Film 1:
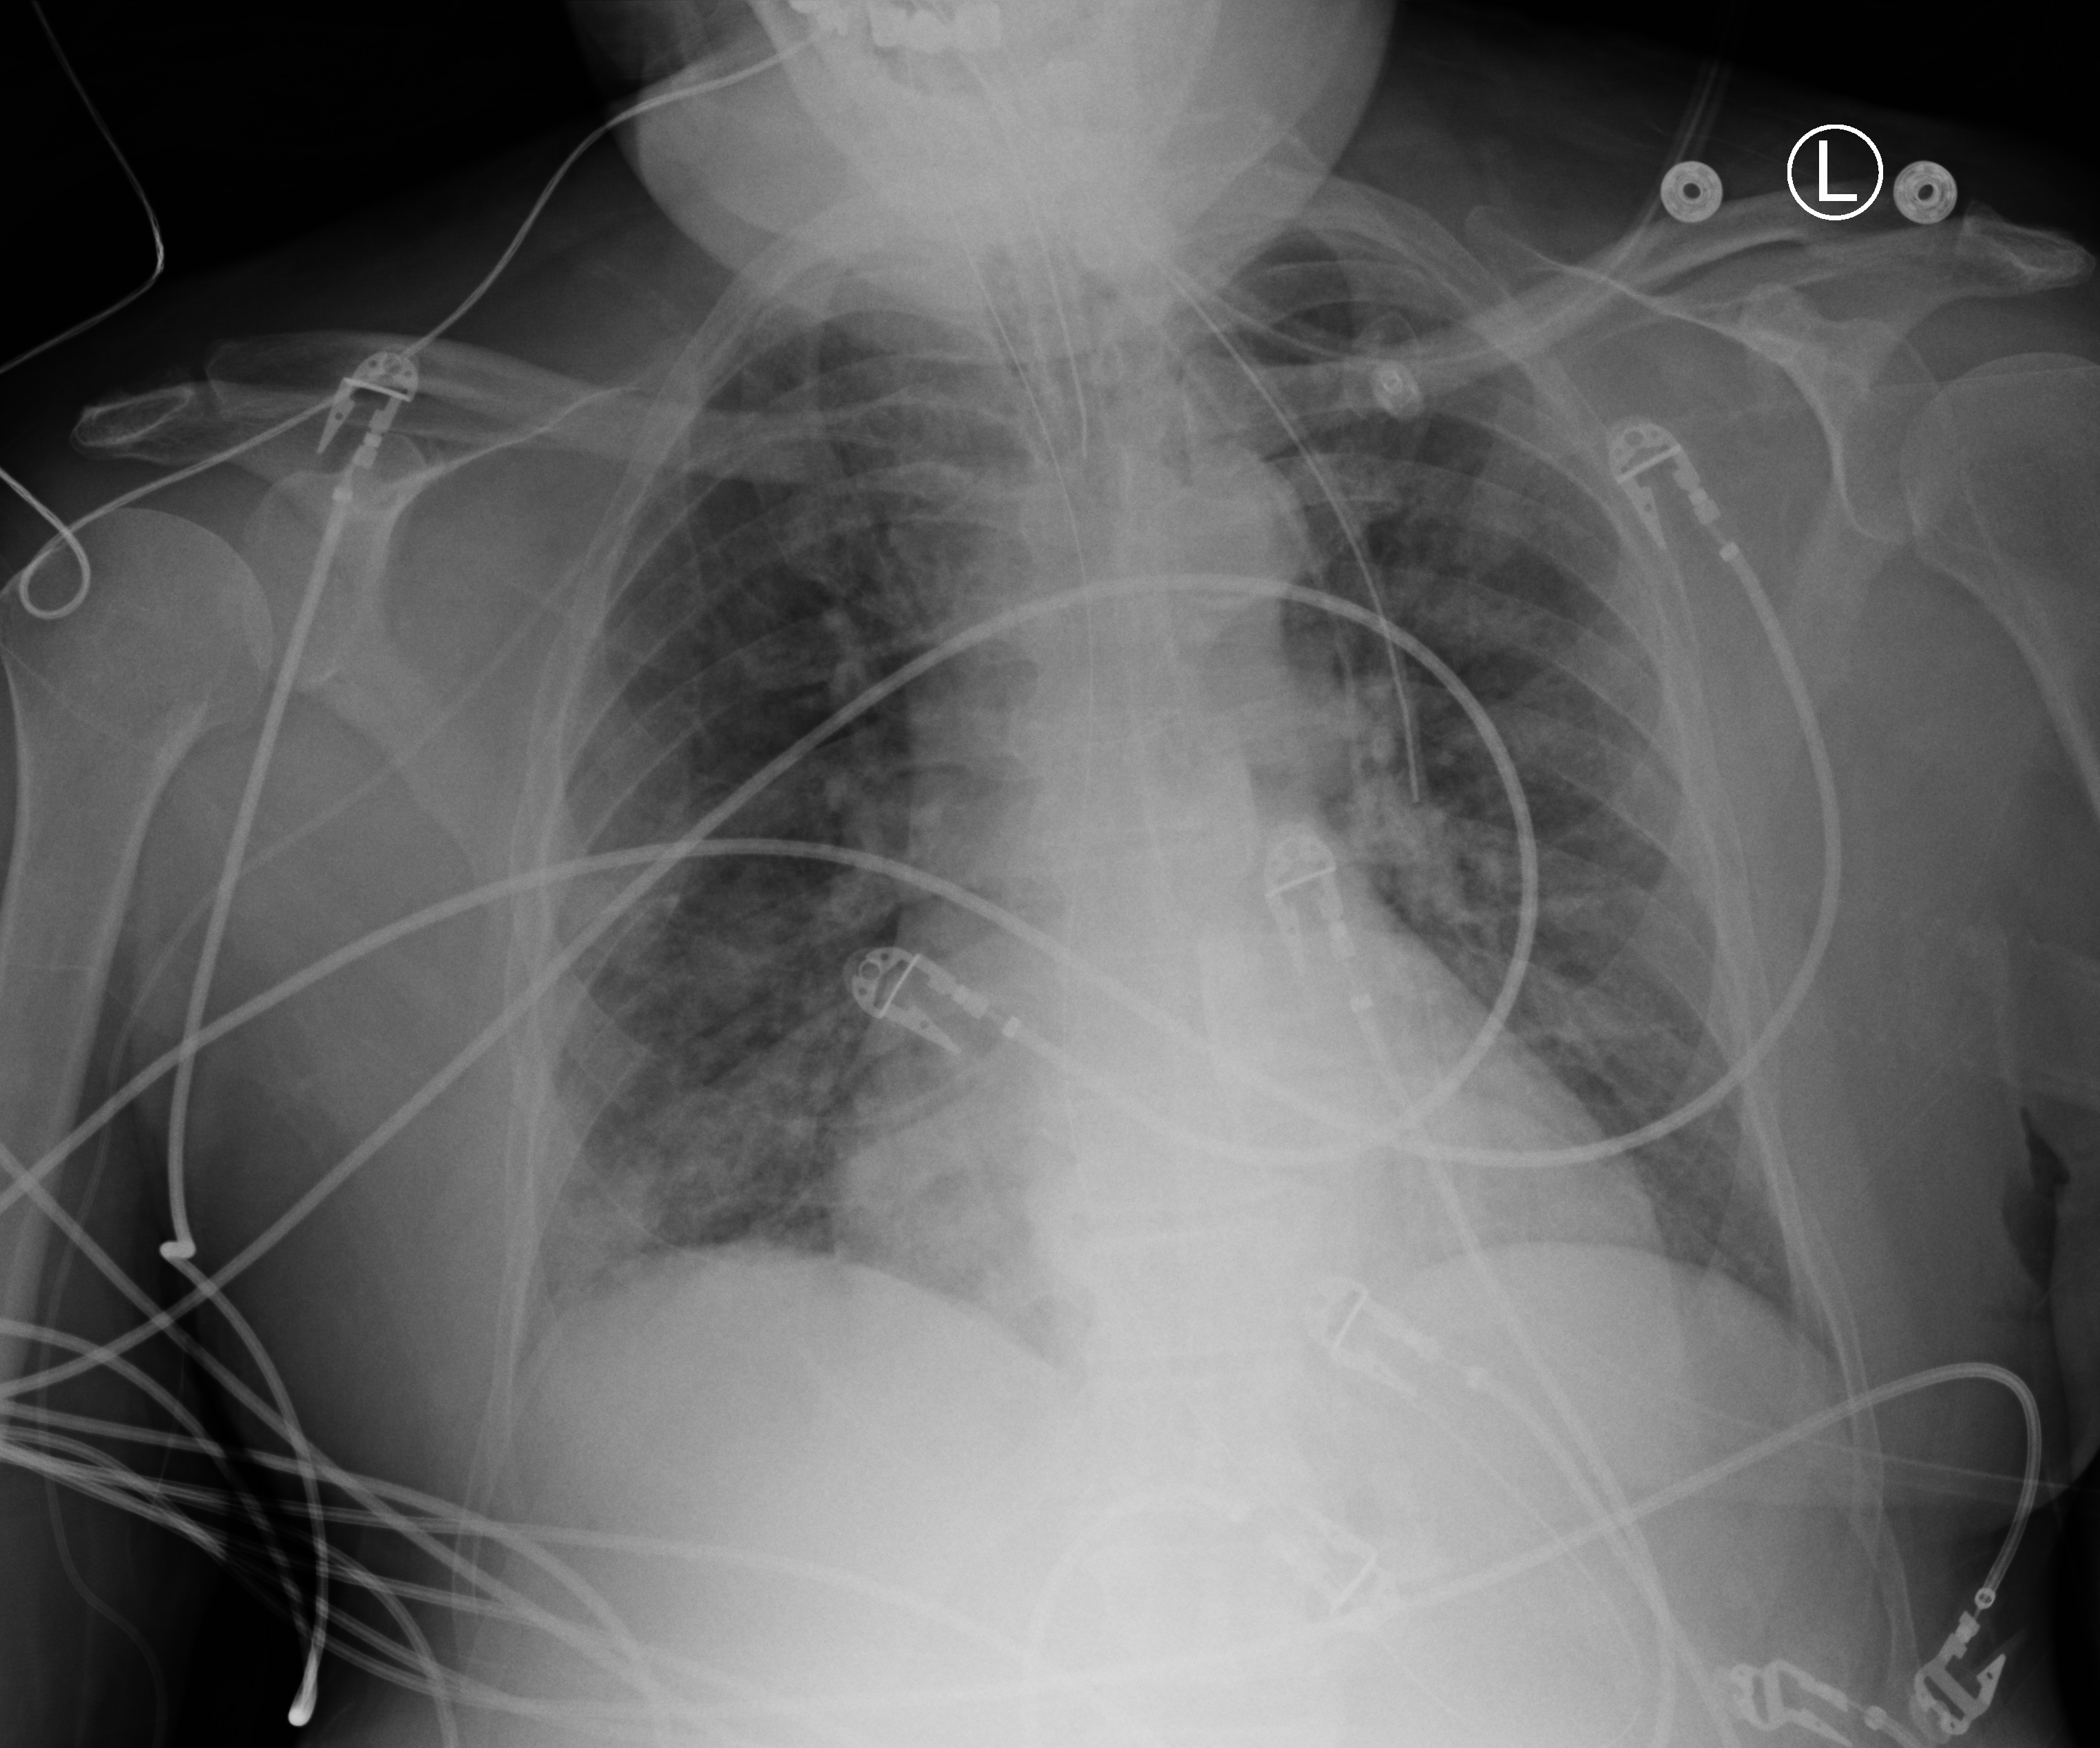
Frontal chest radiograph.
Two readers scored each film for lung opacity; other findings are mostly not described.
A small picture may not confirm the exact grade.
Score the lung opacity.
Right lung: ground-glass opacity, involving 25–50%. Left lung: ground-glass opacity, involving up to 50% (readers differ).
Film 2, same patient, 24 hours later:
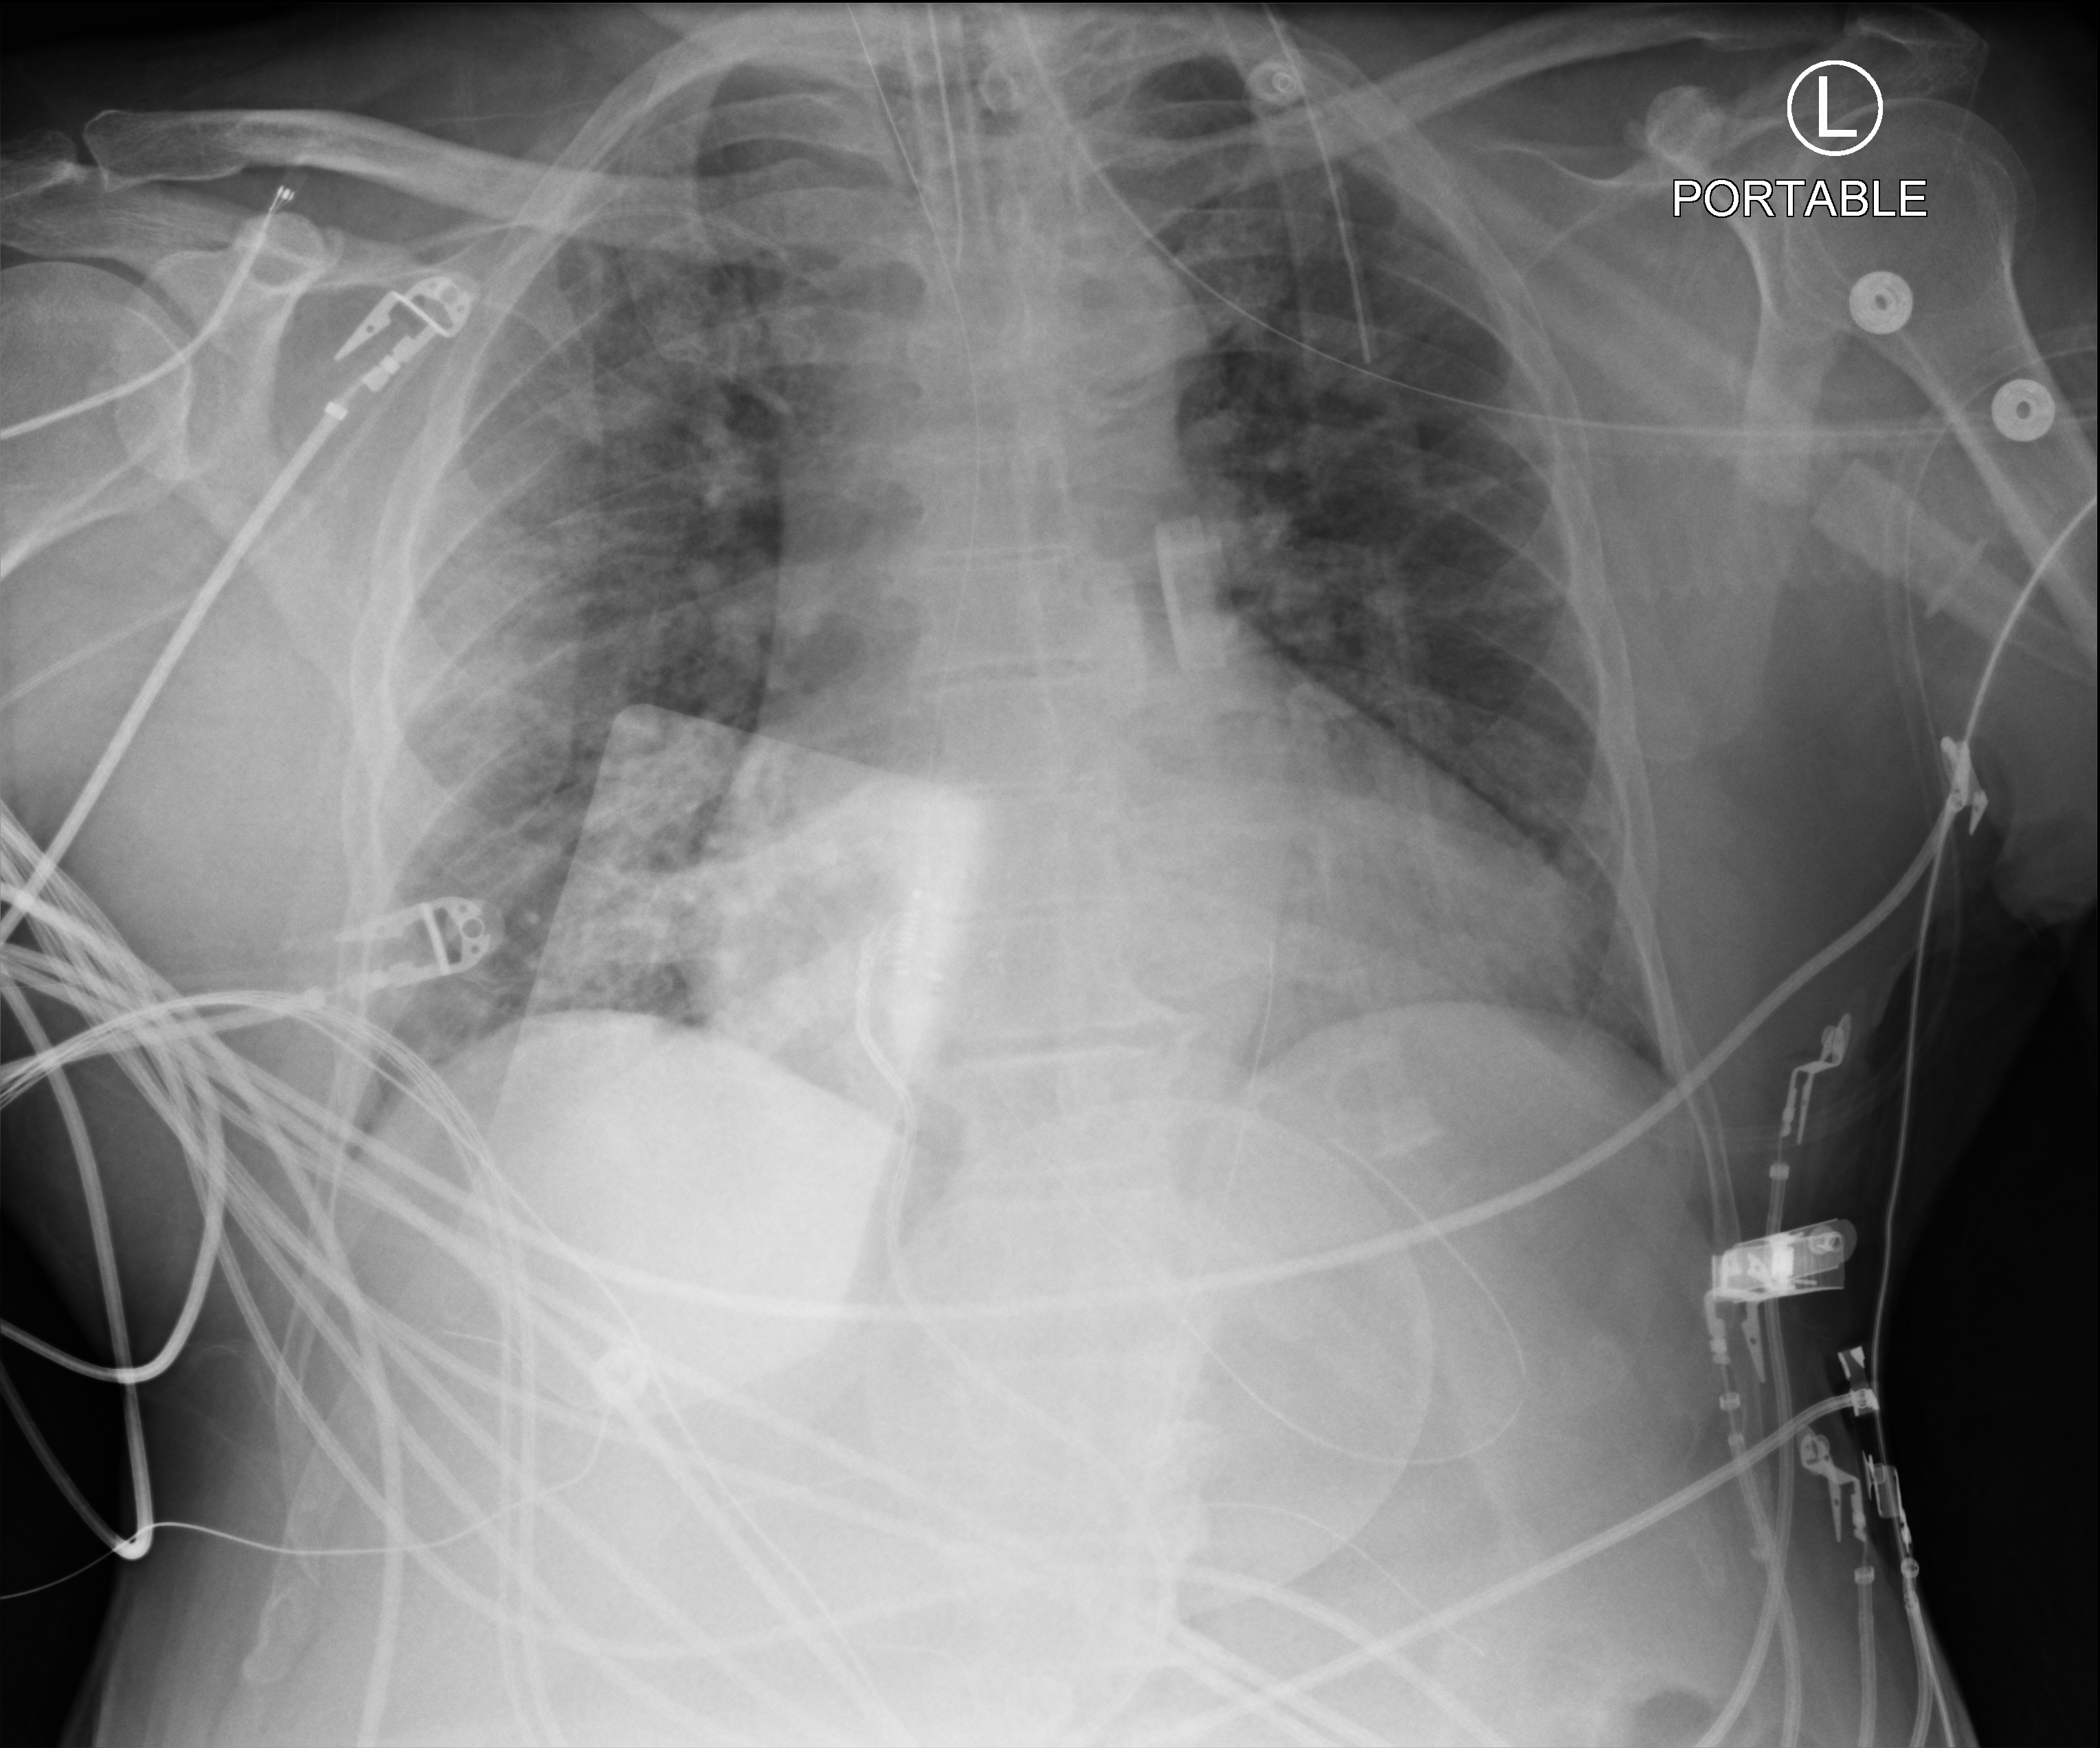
Right lung: ground-glass opacity, involving up to 50% (readers differ). Left lung: ground-glass opacity, involving under 25%.
Mean total extent fell from 3.5 of 8 on the first film to 2.5 on the last.